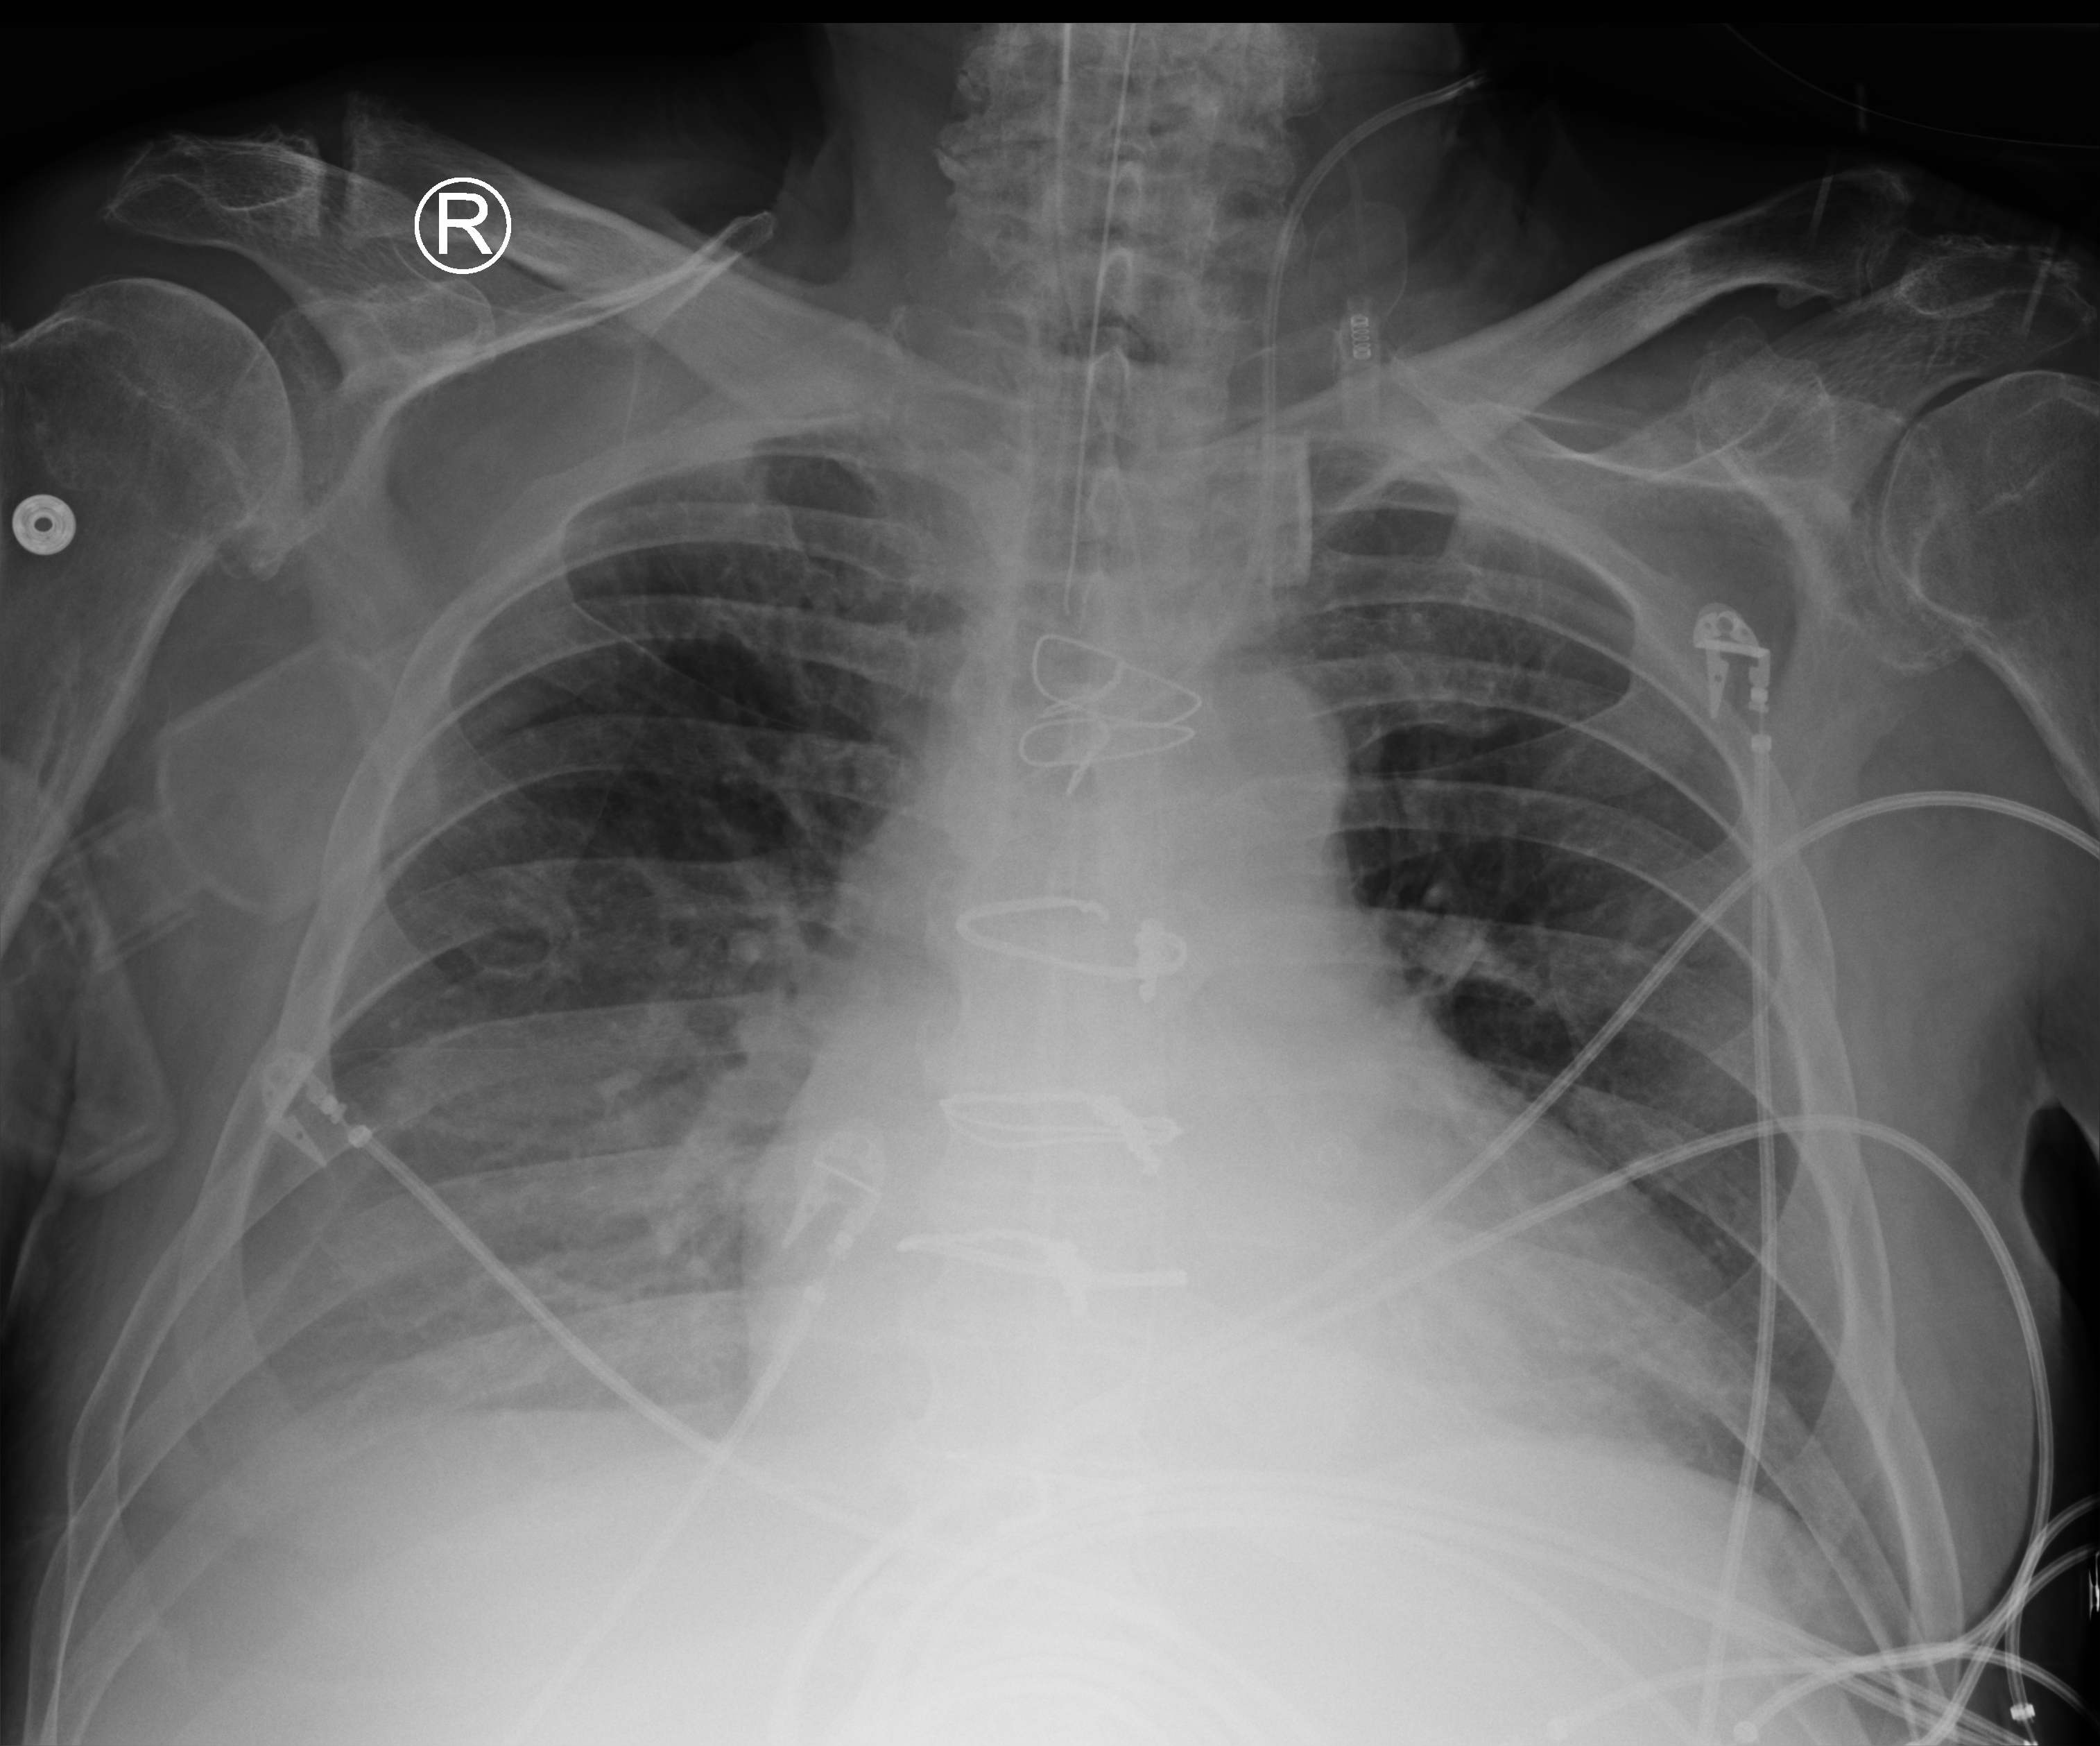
Frontal chest film.
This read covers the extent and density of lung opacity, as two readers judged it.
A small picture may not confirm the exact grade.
Right lung: one reader saw mixed opacity, mostly ground-glass, involving 51–75%; the other saw ground-glass opacity, involving 25–50%. Left lung: one reader saw mixed opacity, mostly ground-glass, involving under 25%; the other saw ground-glass opacity, involving under 25%.